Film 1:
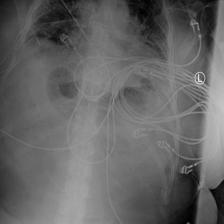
Frontal chest radiograph.
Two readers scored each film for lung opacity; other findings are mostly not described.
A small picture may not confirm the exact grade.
Right lung: ground-glass opacity, involving over 75%. Left lung: one reader saw ground-glass opacity, involving over 75%; the other saw mixed opacity, mostly ground-glass, involving 25–50%.
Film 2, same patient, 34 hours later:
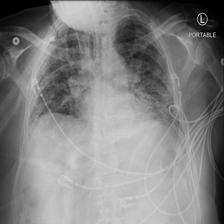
Right lung: ground-glass opacity, involving over 75%. Left lung: one reader saw ground-glass opacity, involving 51–75%; the other saw mixed opacity, mostly ground-glass, involving 25–50%.
From the first film to the last, mean total extent fell from 7 to 6.5 of 8.